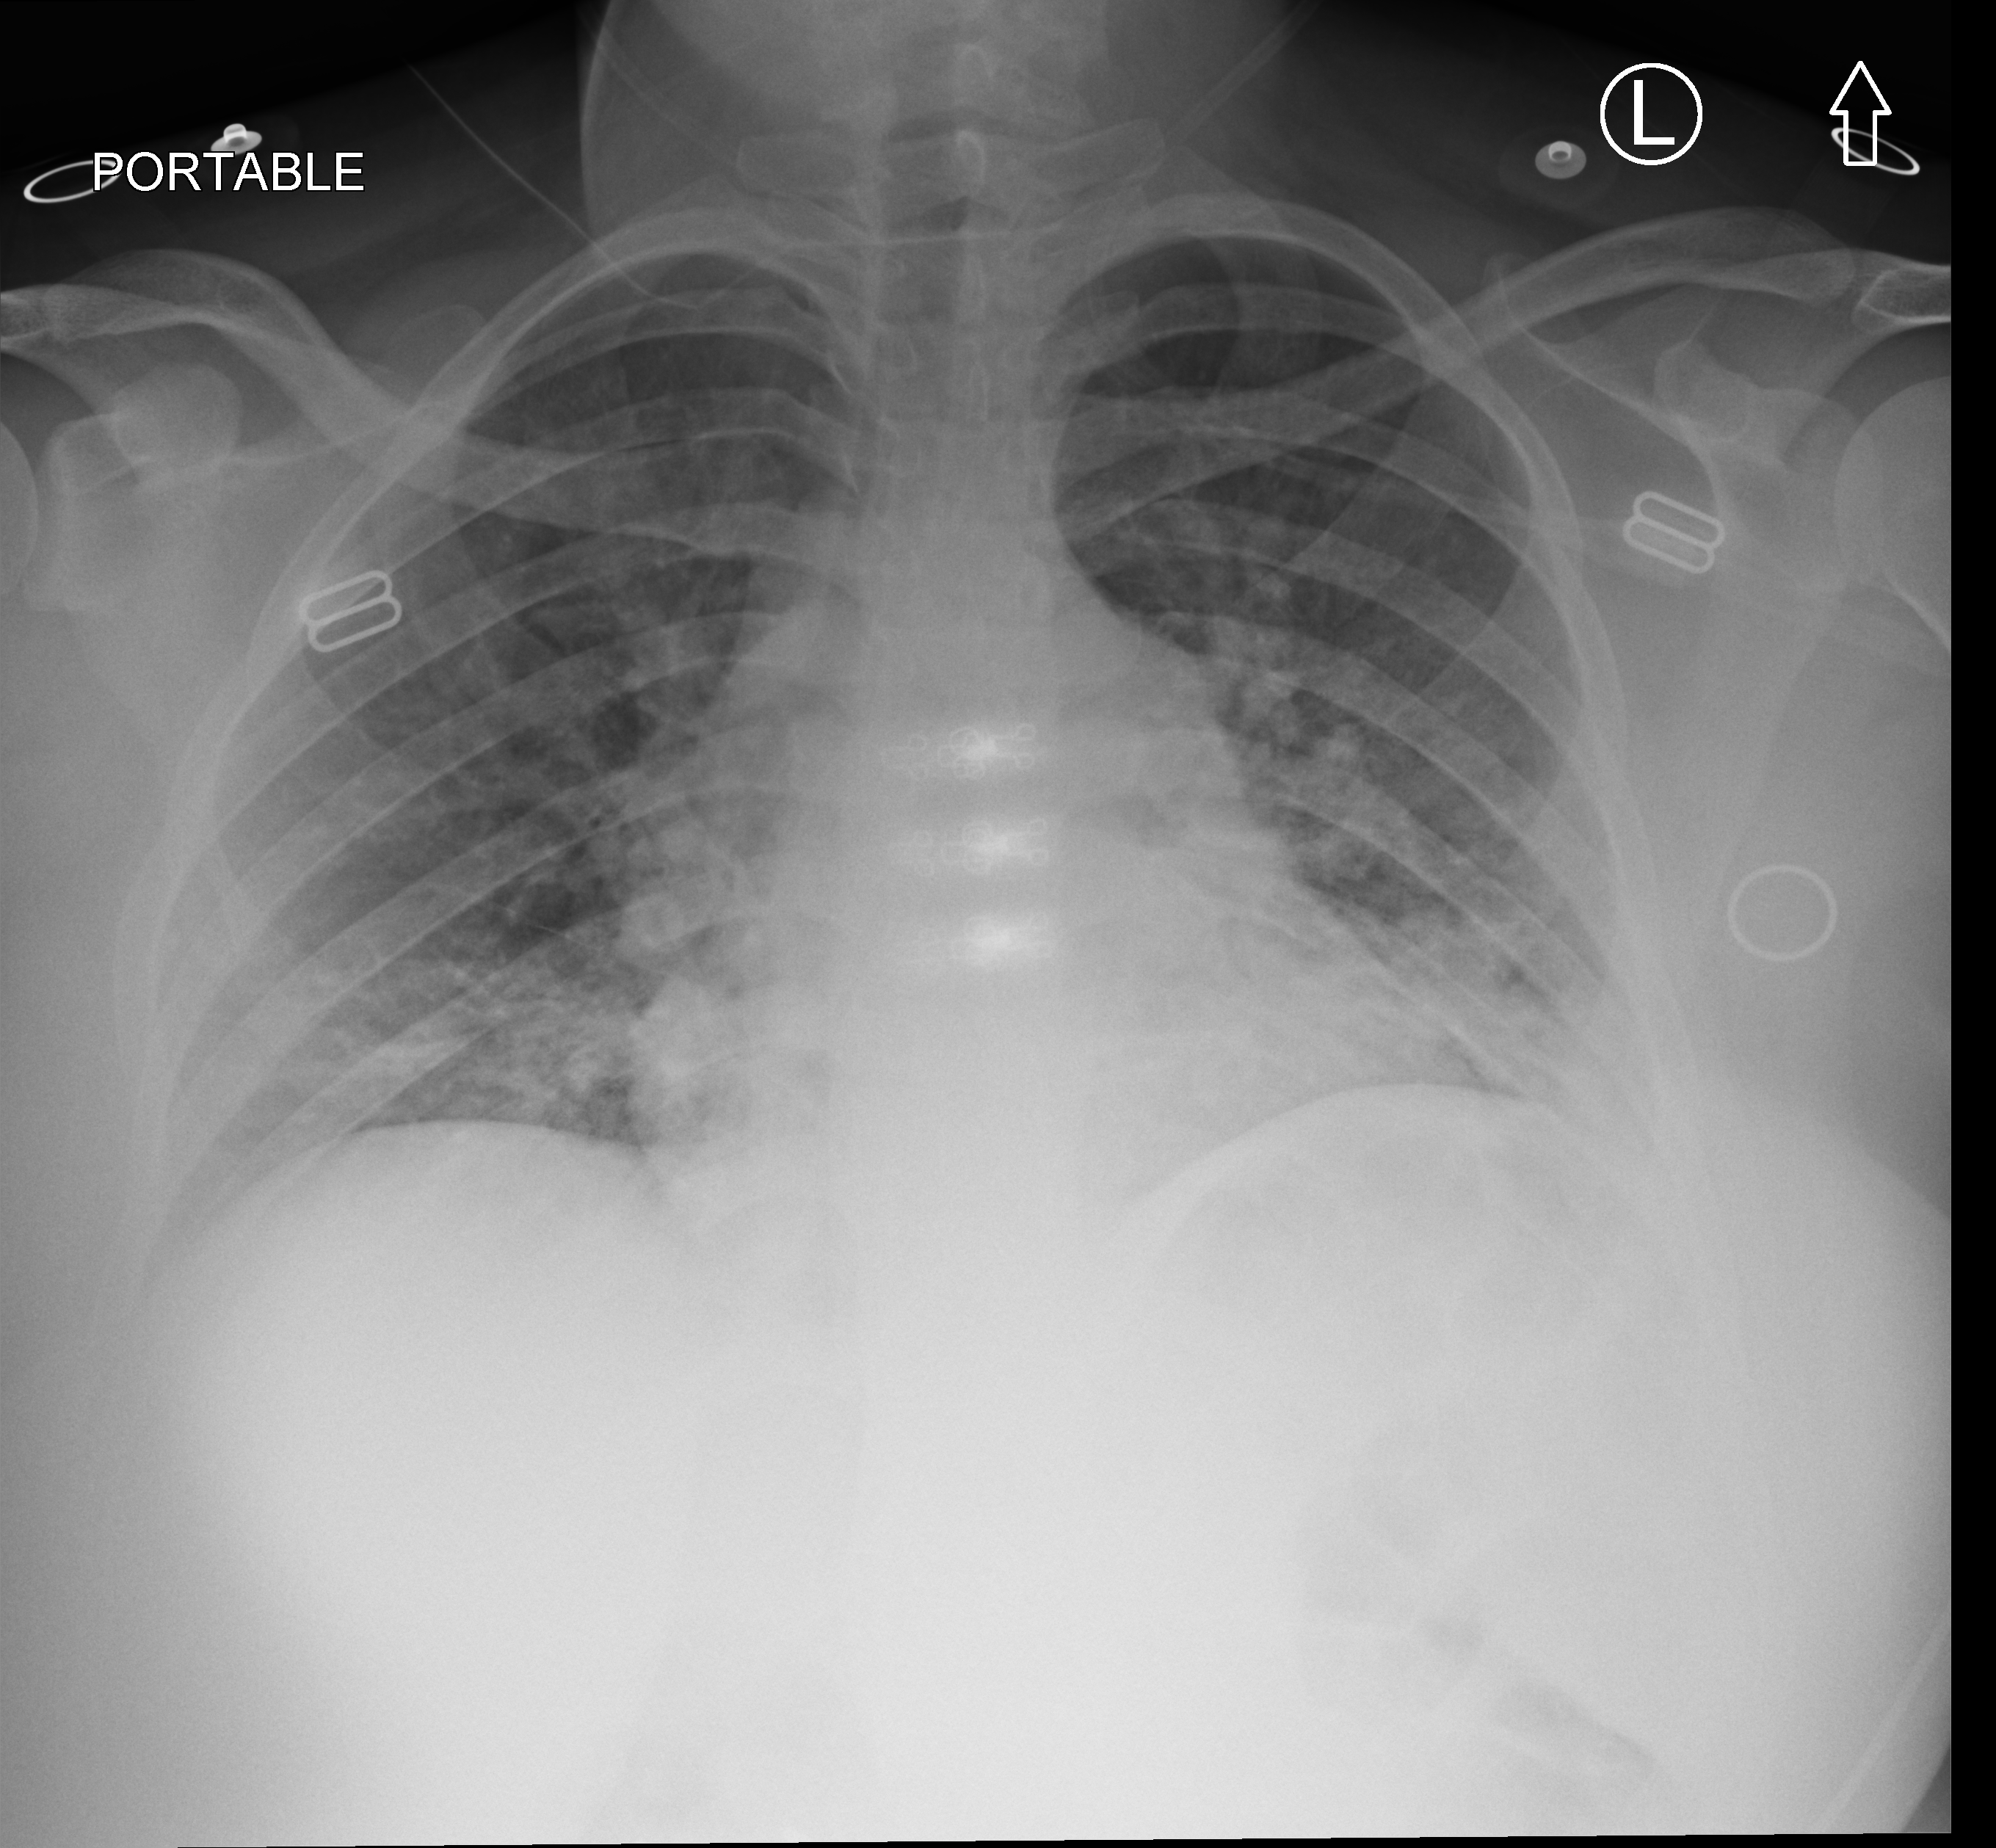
Frontal chest film.
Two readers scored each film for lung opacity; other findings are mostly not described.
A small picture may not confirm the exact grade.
Right lung: mixed opacity, mostly ground-glass, involving 25–50%. Left lung: mixed opacity, mostly ground-glass, involving 51–75%.